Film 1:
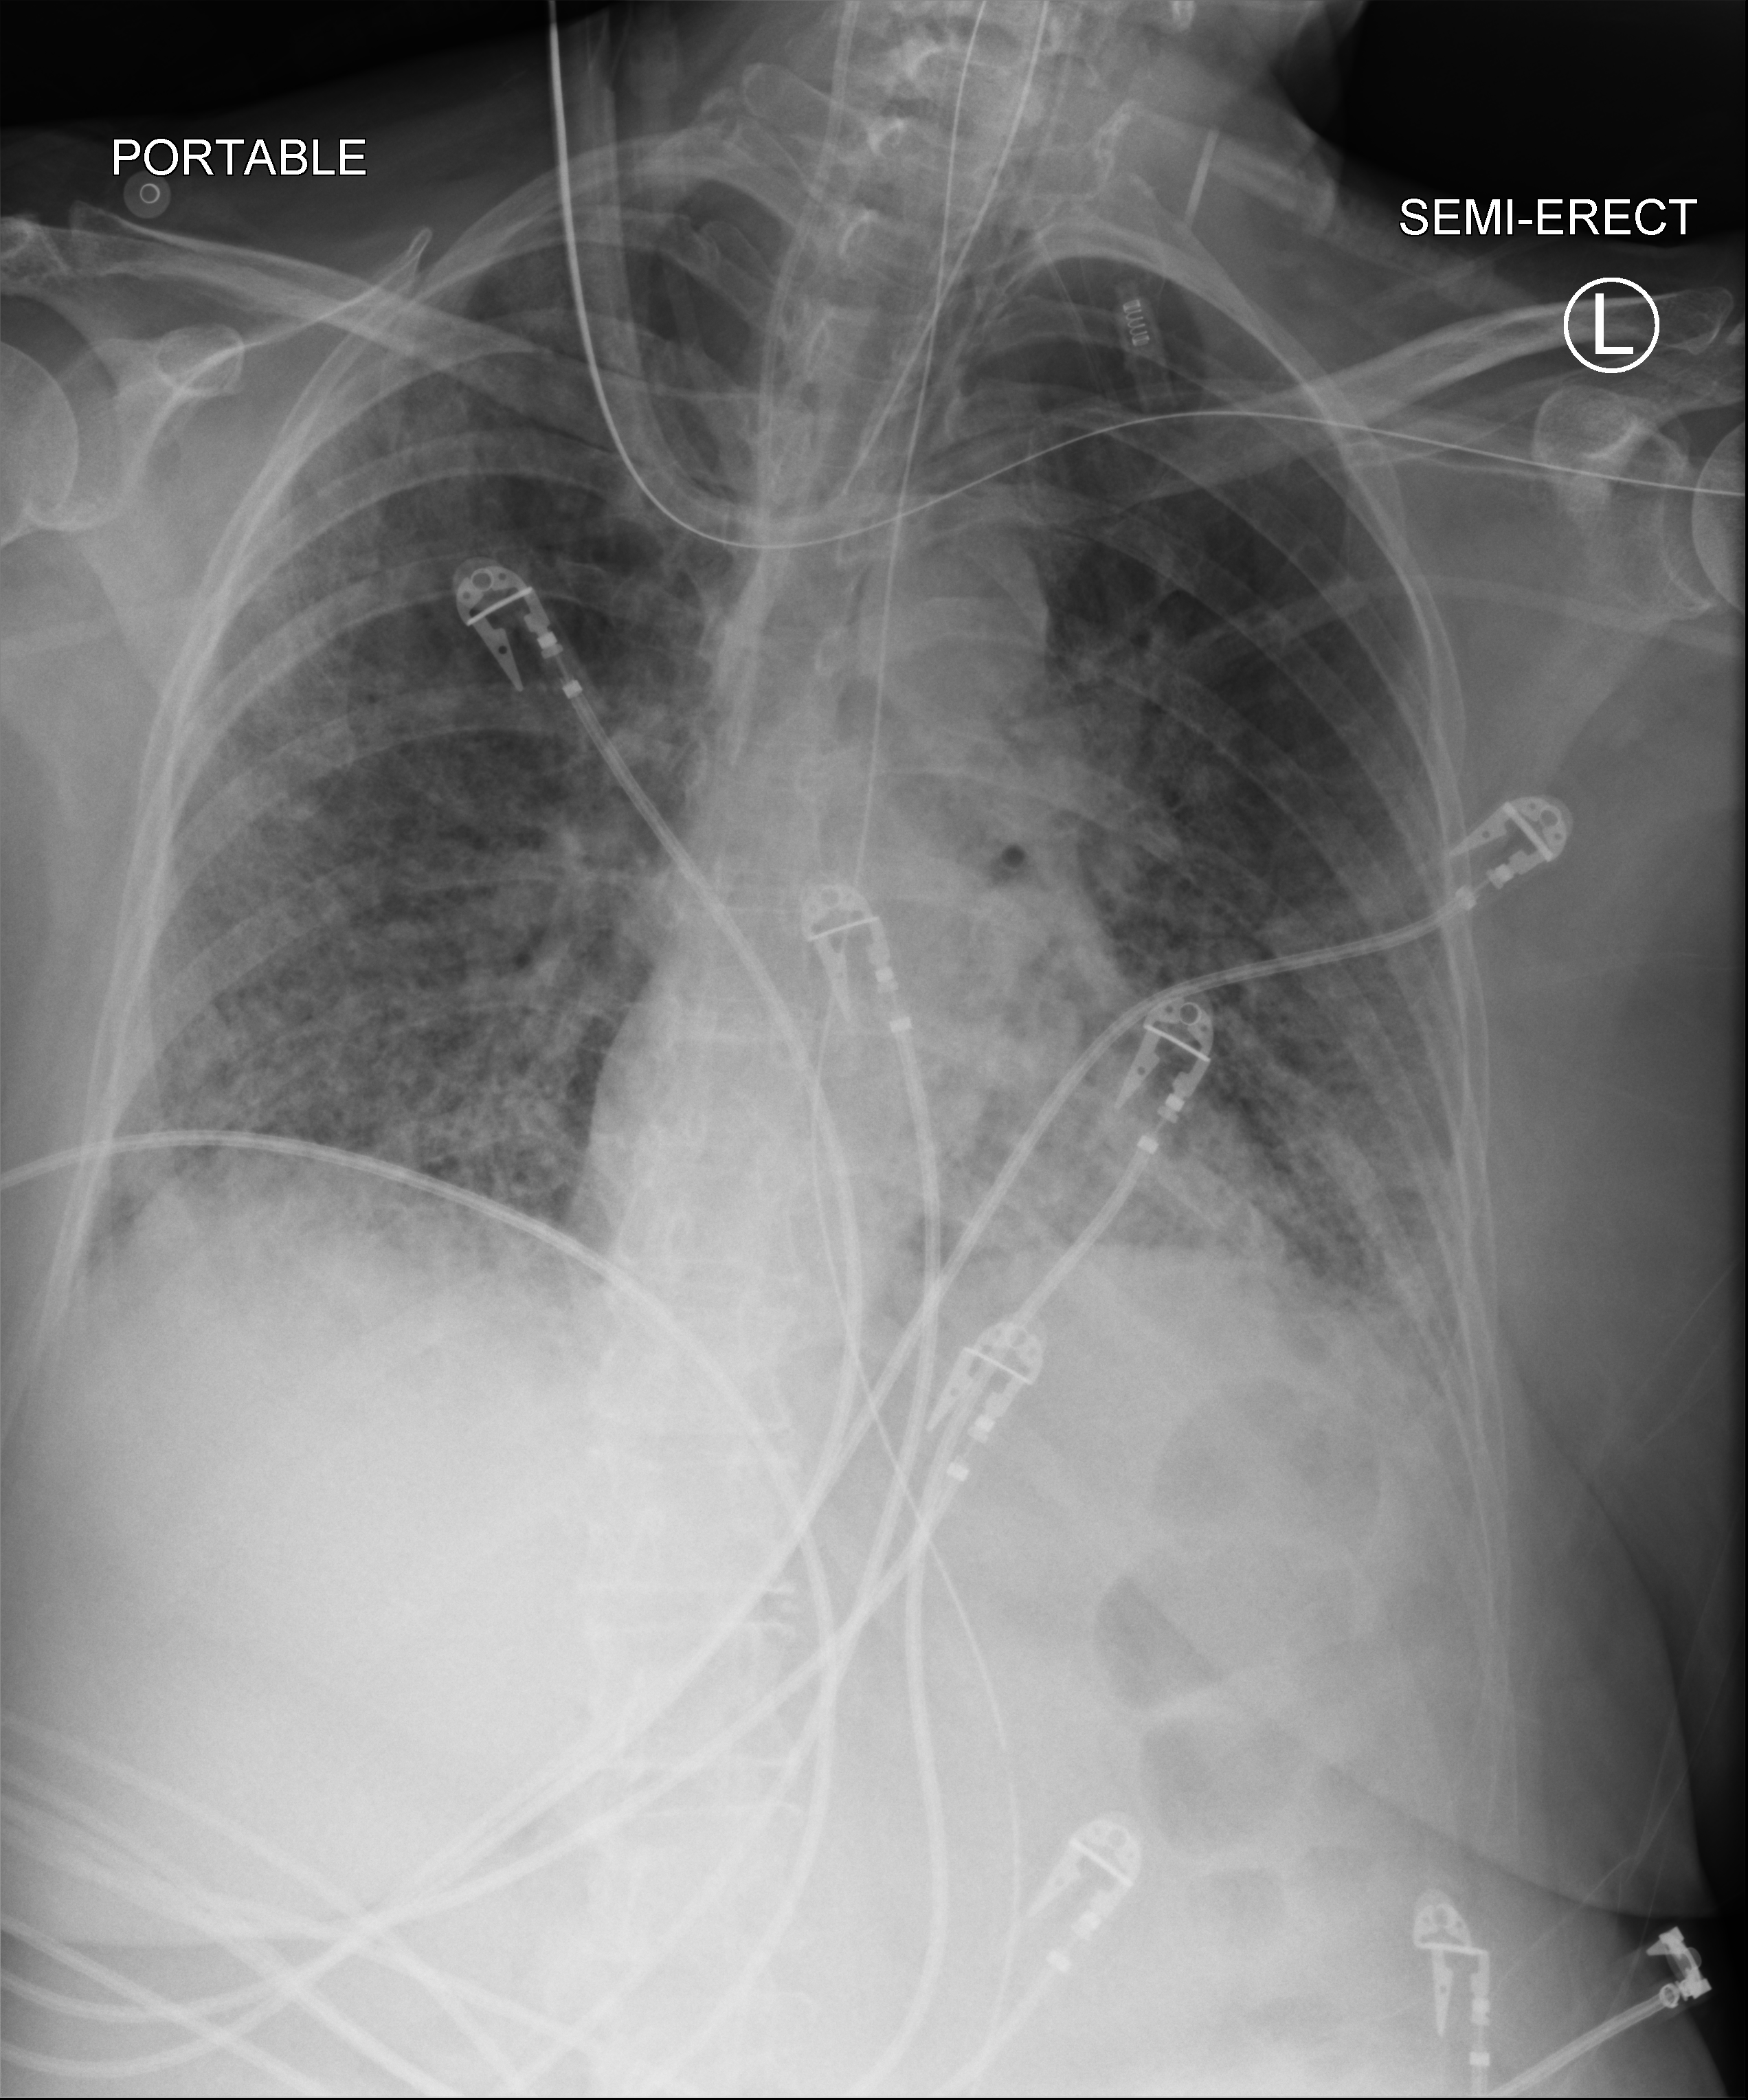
Frontal chest film.
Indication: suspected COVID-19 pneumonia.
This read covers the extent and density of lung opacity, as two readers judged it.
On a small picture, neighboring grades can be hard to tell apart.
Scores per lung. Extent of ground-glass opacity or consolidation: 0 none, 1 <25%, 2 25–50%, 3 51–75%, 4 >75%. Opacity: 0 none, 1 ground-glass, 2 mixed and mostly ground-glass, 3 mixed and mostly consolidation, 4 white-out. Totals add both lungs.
Reader 1: extent right 3, left 2 (total 5); opacity right 1, left 2 (total 3).
Reader 2: extent right 3, left 2 (total 5); opacity right 2, left 2 (total 4).
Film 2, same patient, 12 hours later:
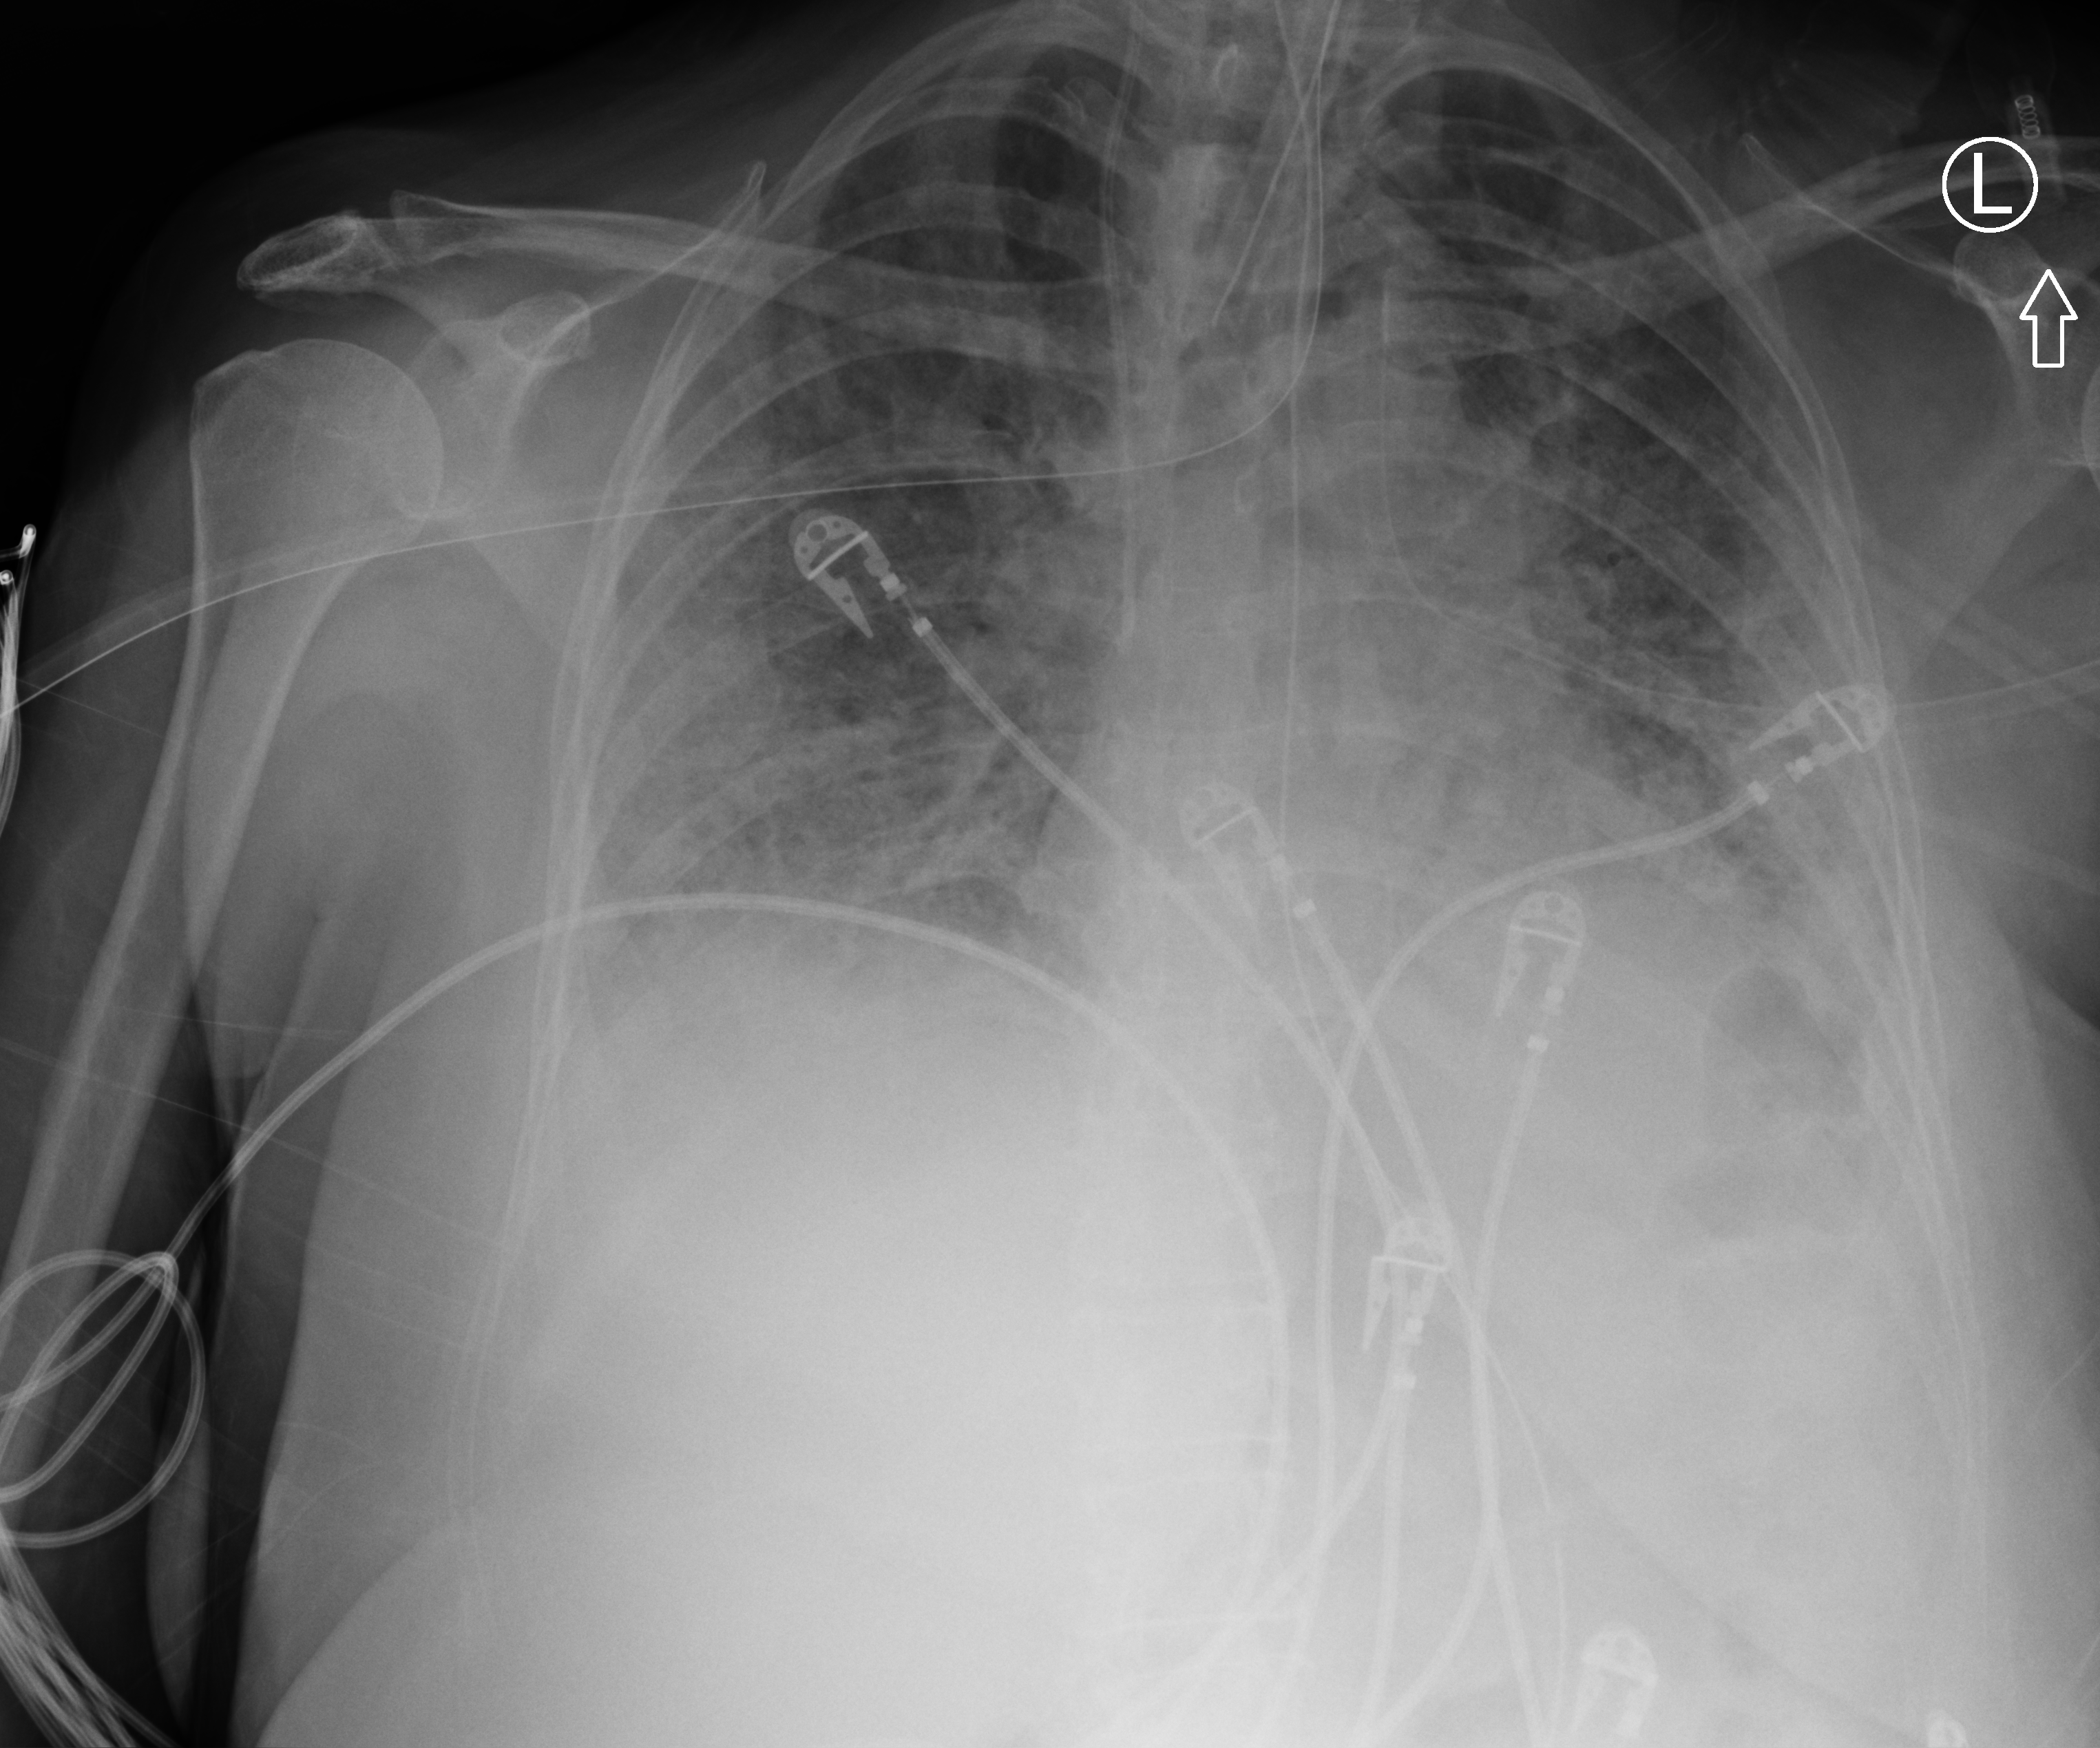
Reader 1: extent right 3, left 2 (total 5); opacity right 1, left 2 (total 3).
Reader 2: extent right 4, left 3 (total 7); opacity right 2, left 3 (total 5).
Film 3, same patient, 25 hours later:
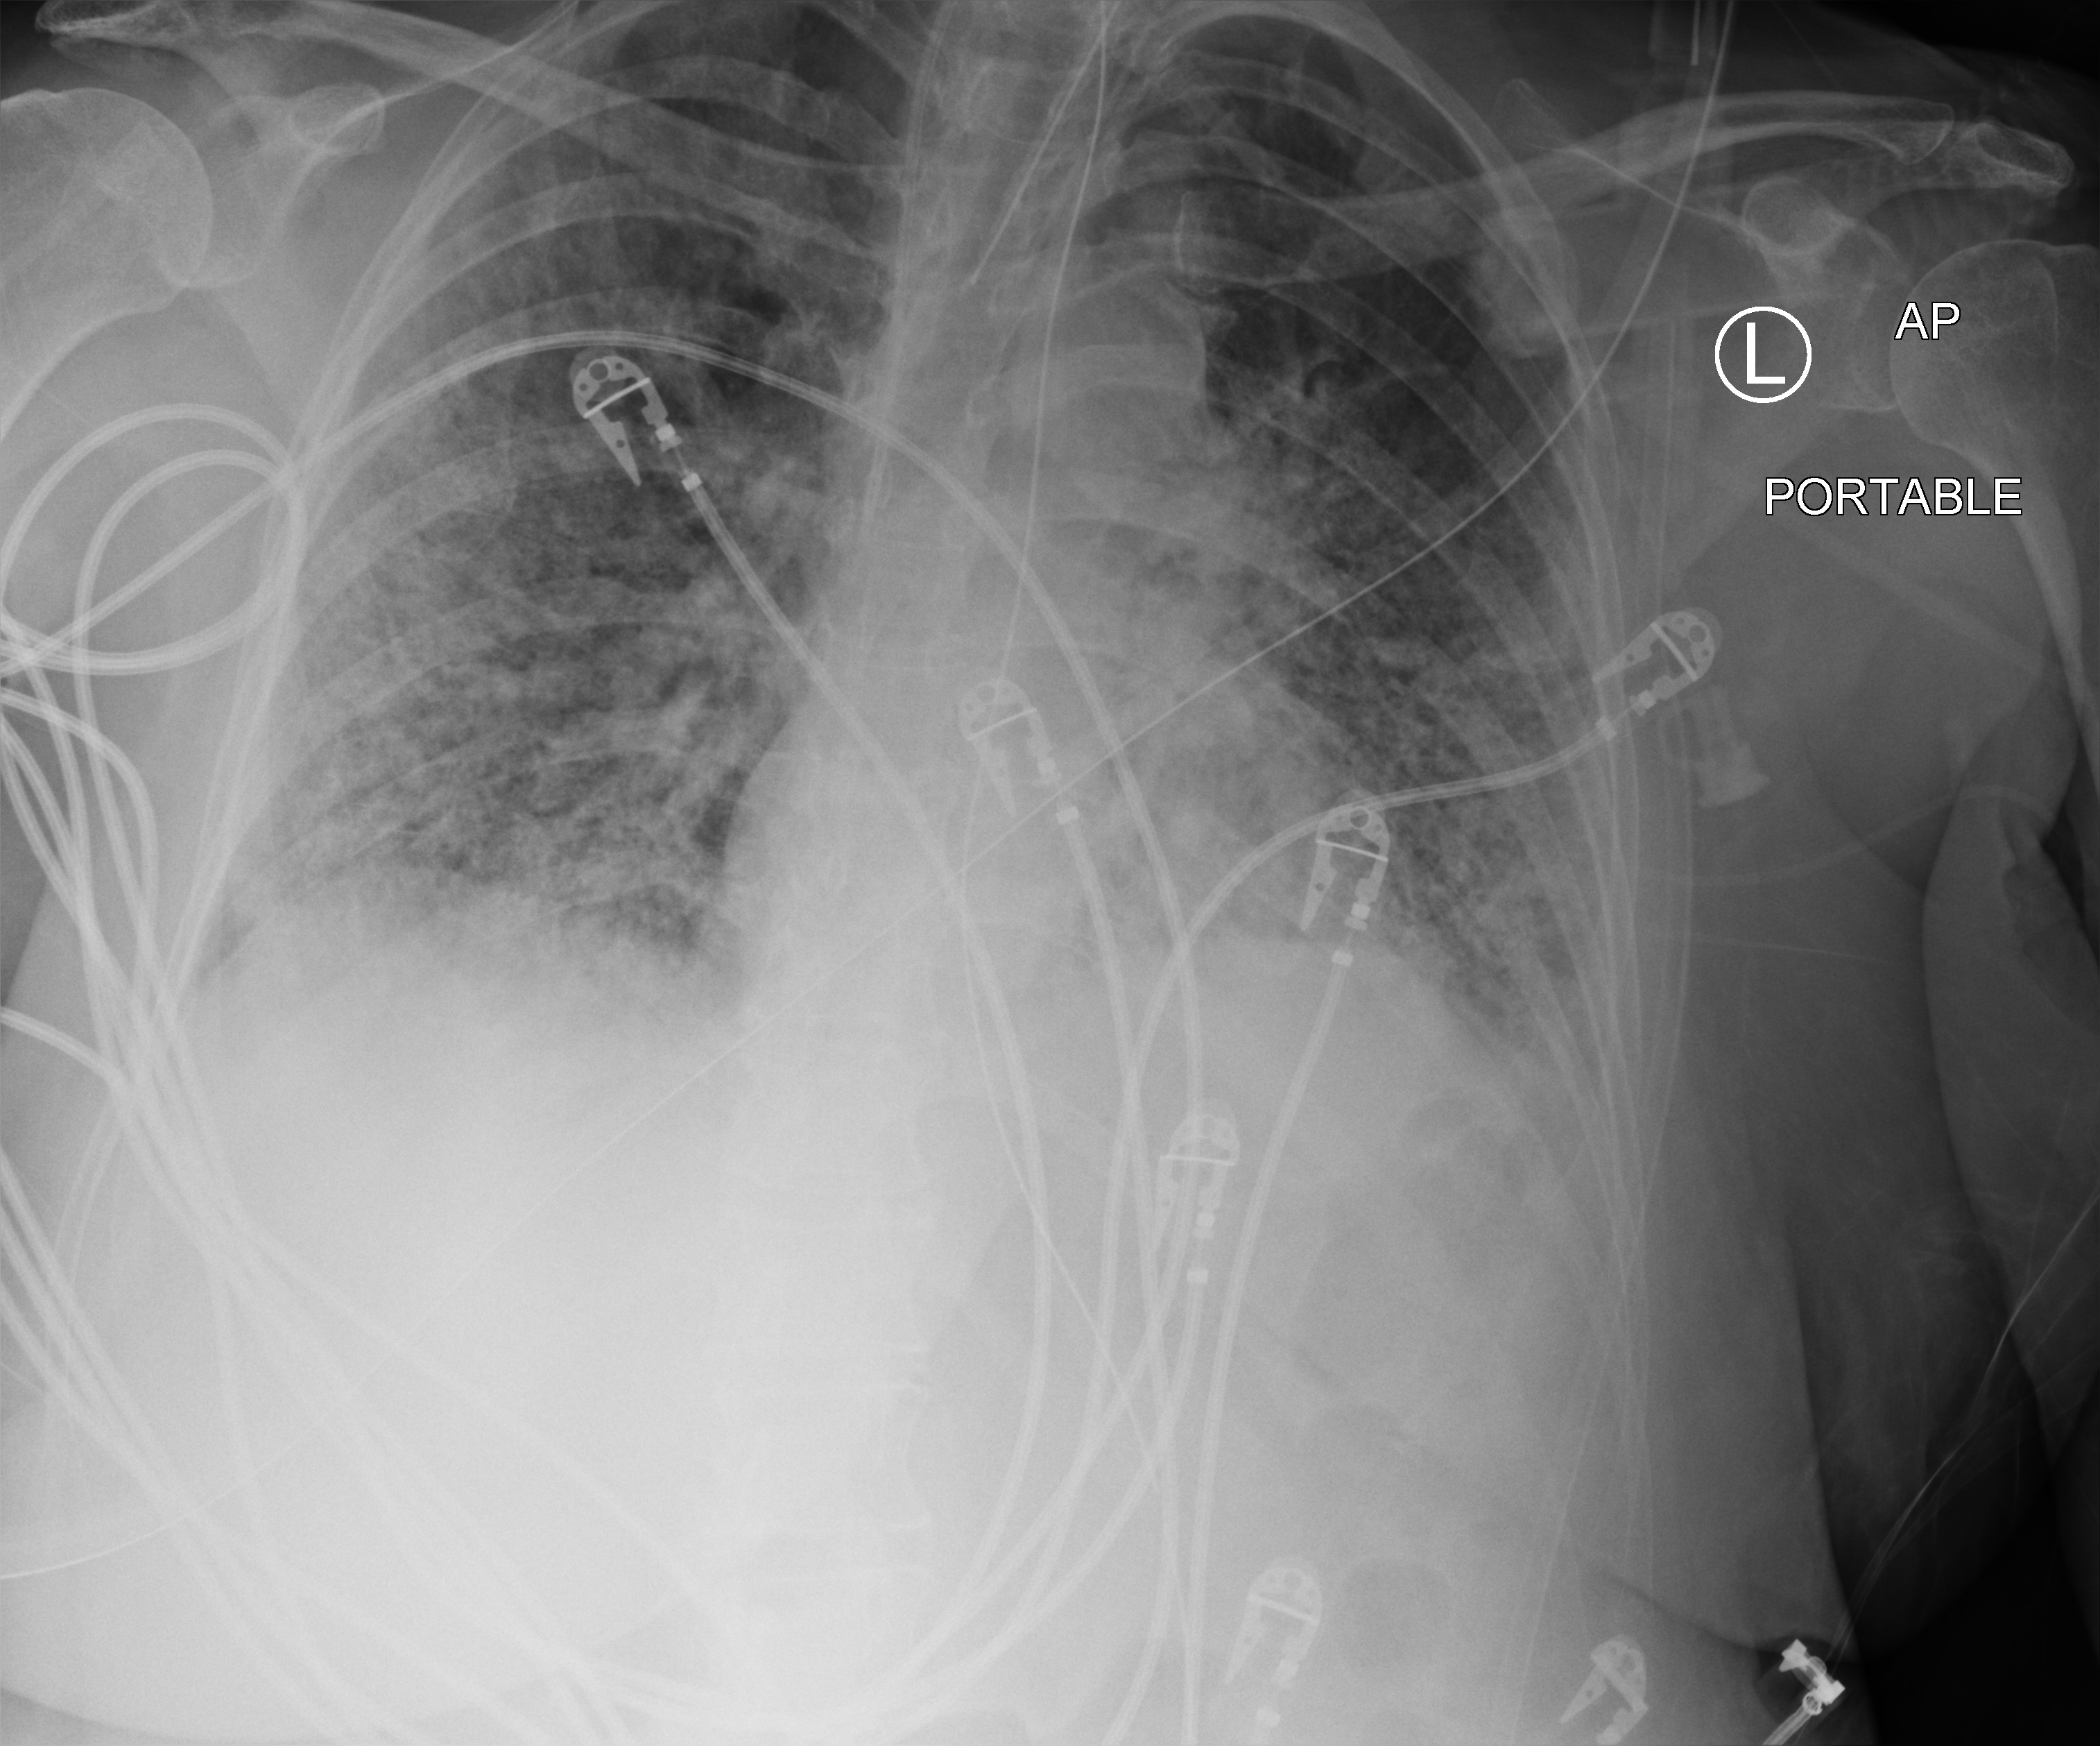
Reader 1: extent right 3, left 2 (total 5); opacity right 1, left 2 (total 3).
Reader 2: extent right 4, left 3 (total 7); opacity right 2, left 3 (total 5).
Mean total extent rose from 5 of 8 on the first film to 6 on the last.